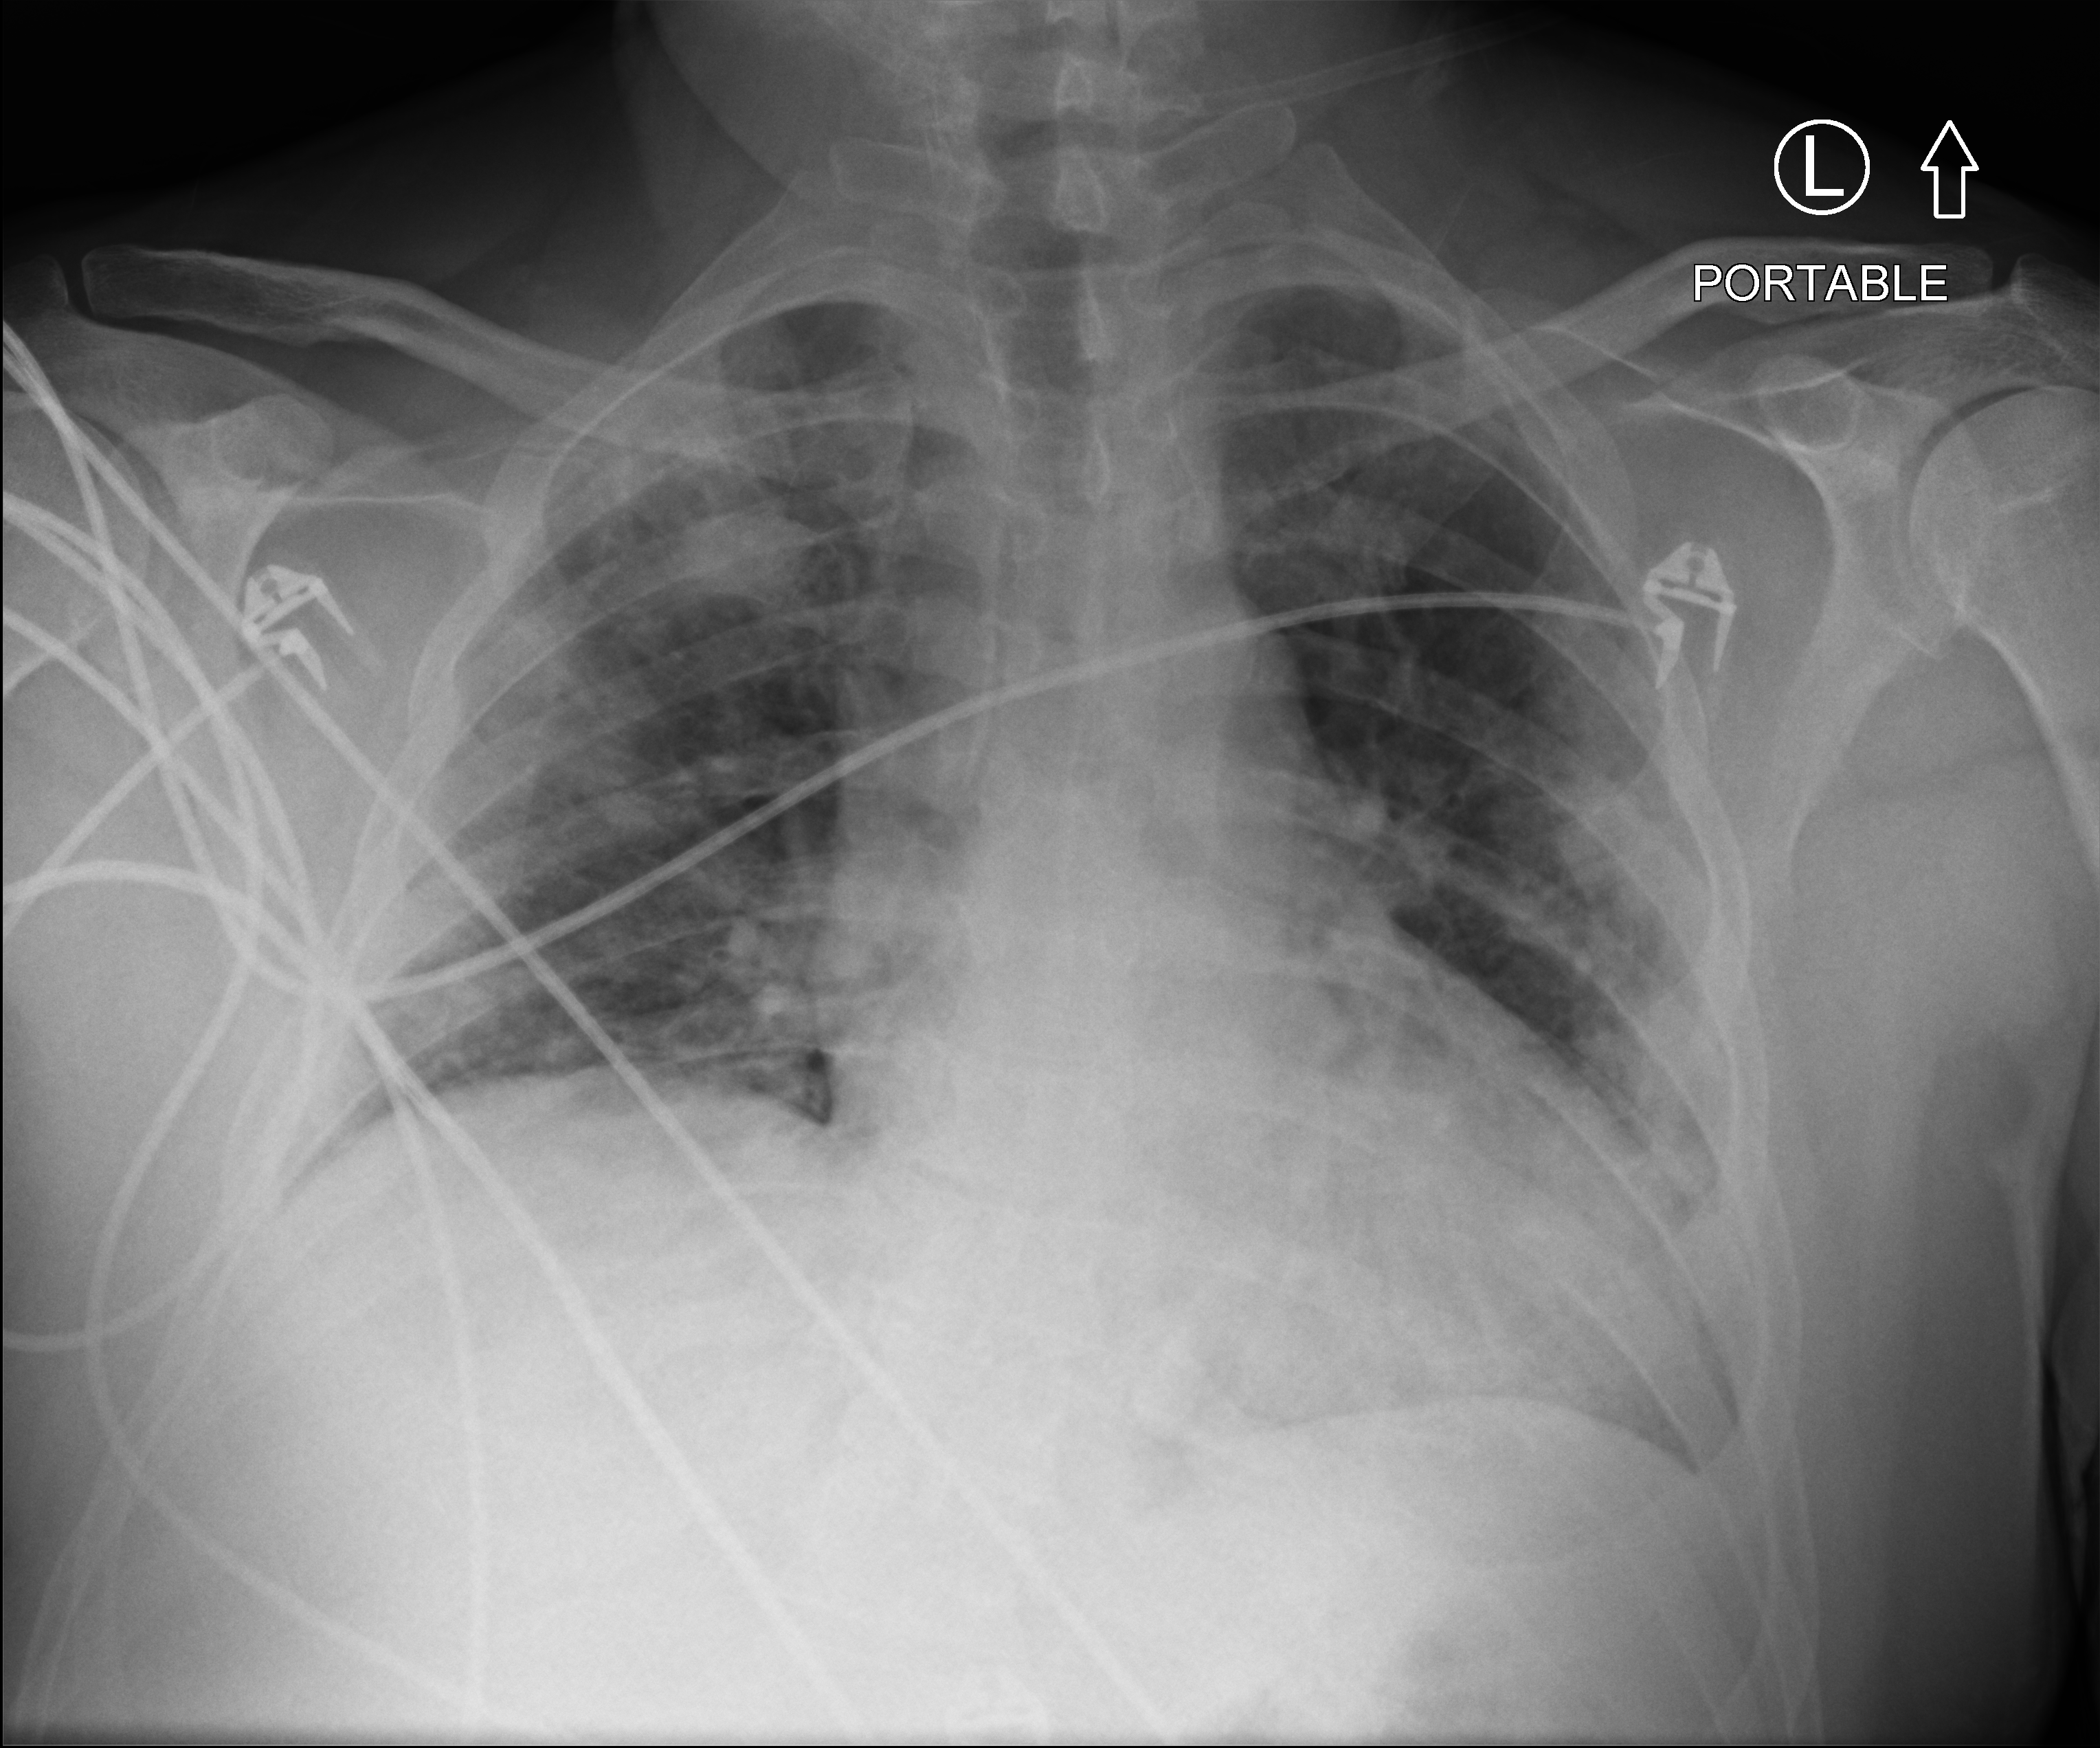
Chest X-ray, frontal view.
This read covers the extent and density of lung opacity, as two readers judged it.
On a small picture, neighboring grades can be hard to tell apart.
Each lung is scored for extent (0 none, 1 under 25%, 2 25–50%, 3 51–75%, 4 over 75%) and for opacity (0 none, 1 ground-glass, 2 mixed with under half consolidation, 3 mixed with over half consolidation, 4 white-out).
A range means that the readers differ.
Right lung extent 2, opacity 1–2; left lung extent 2, opacity 1–2. Mean totals: extent 4 of 8, opacity 3 of 8.